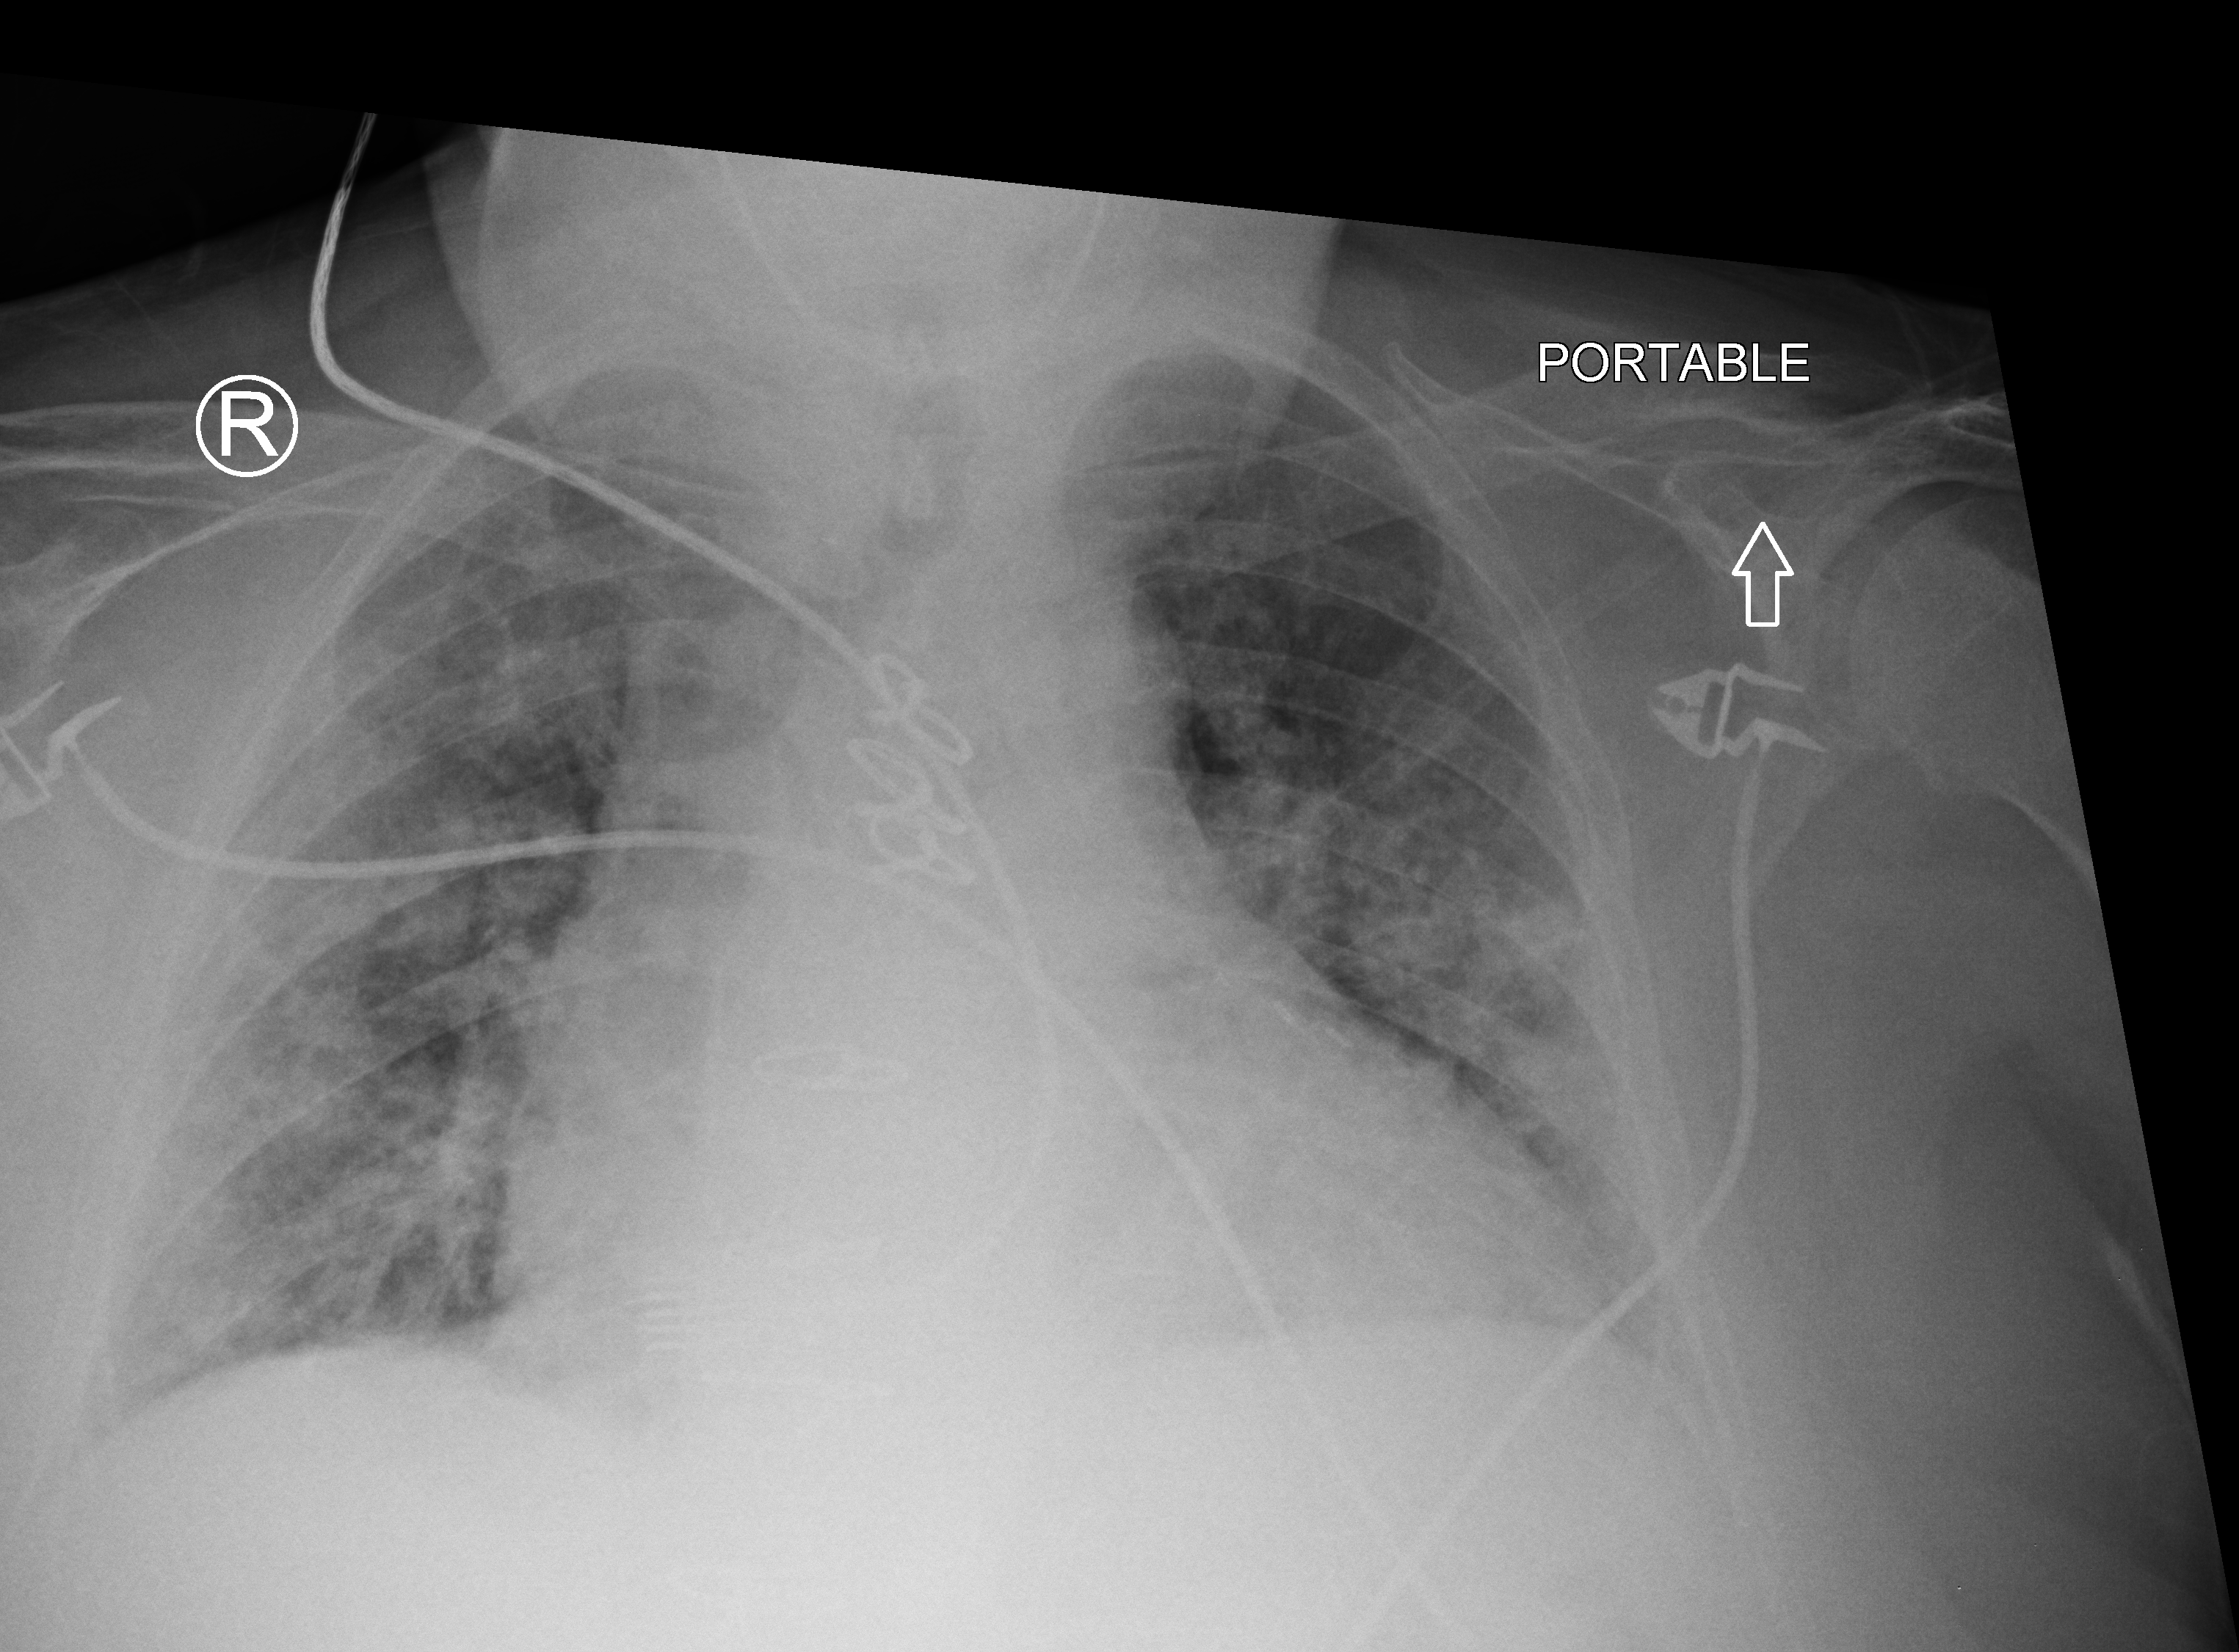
Frontal chest film.
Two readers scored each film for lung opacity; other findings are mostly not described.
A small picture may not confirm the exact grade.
Right lung: mixed opacity, mostly ground-glass, involving 51–75%. Left lung: mixed opacity, mostly ground-glass, involving 25–50%.